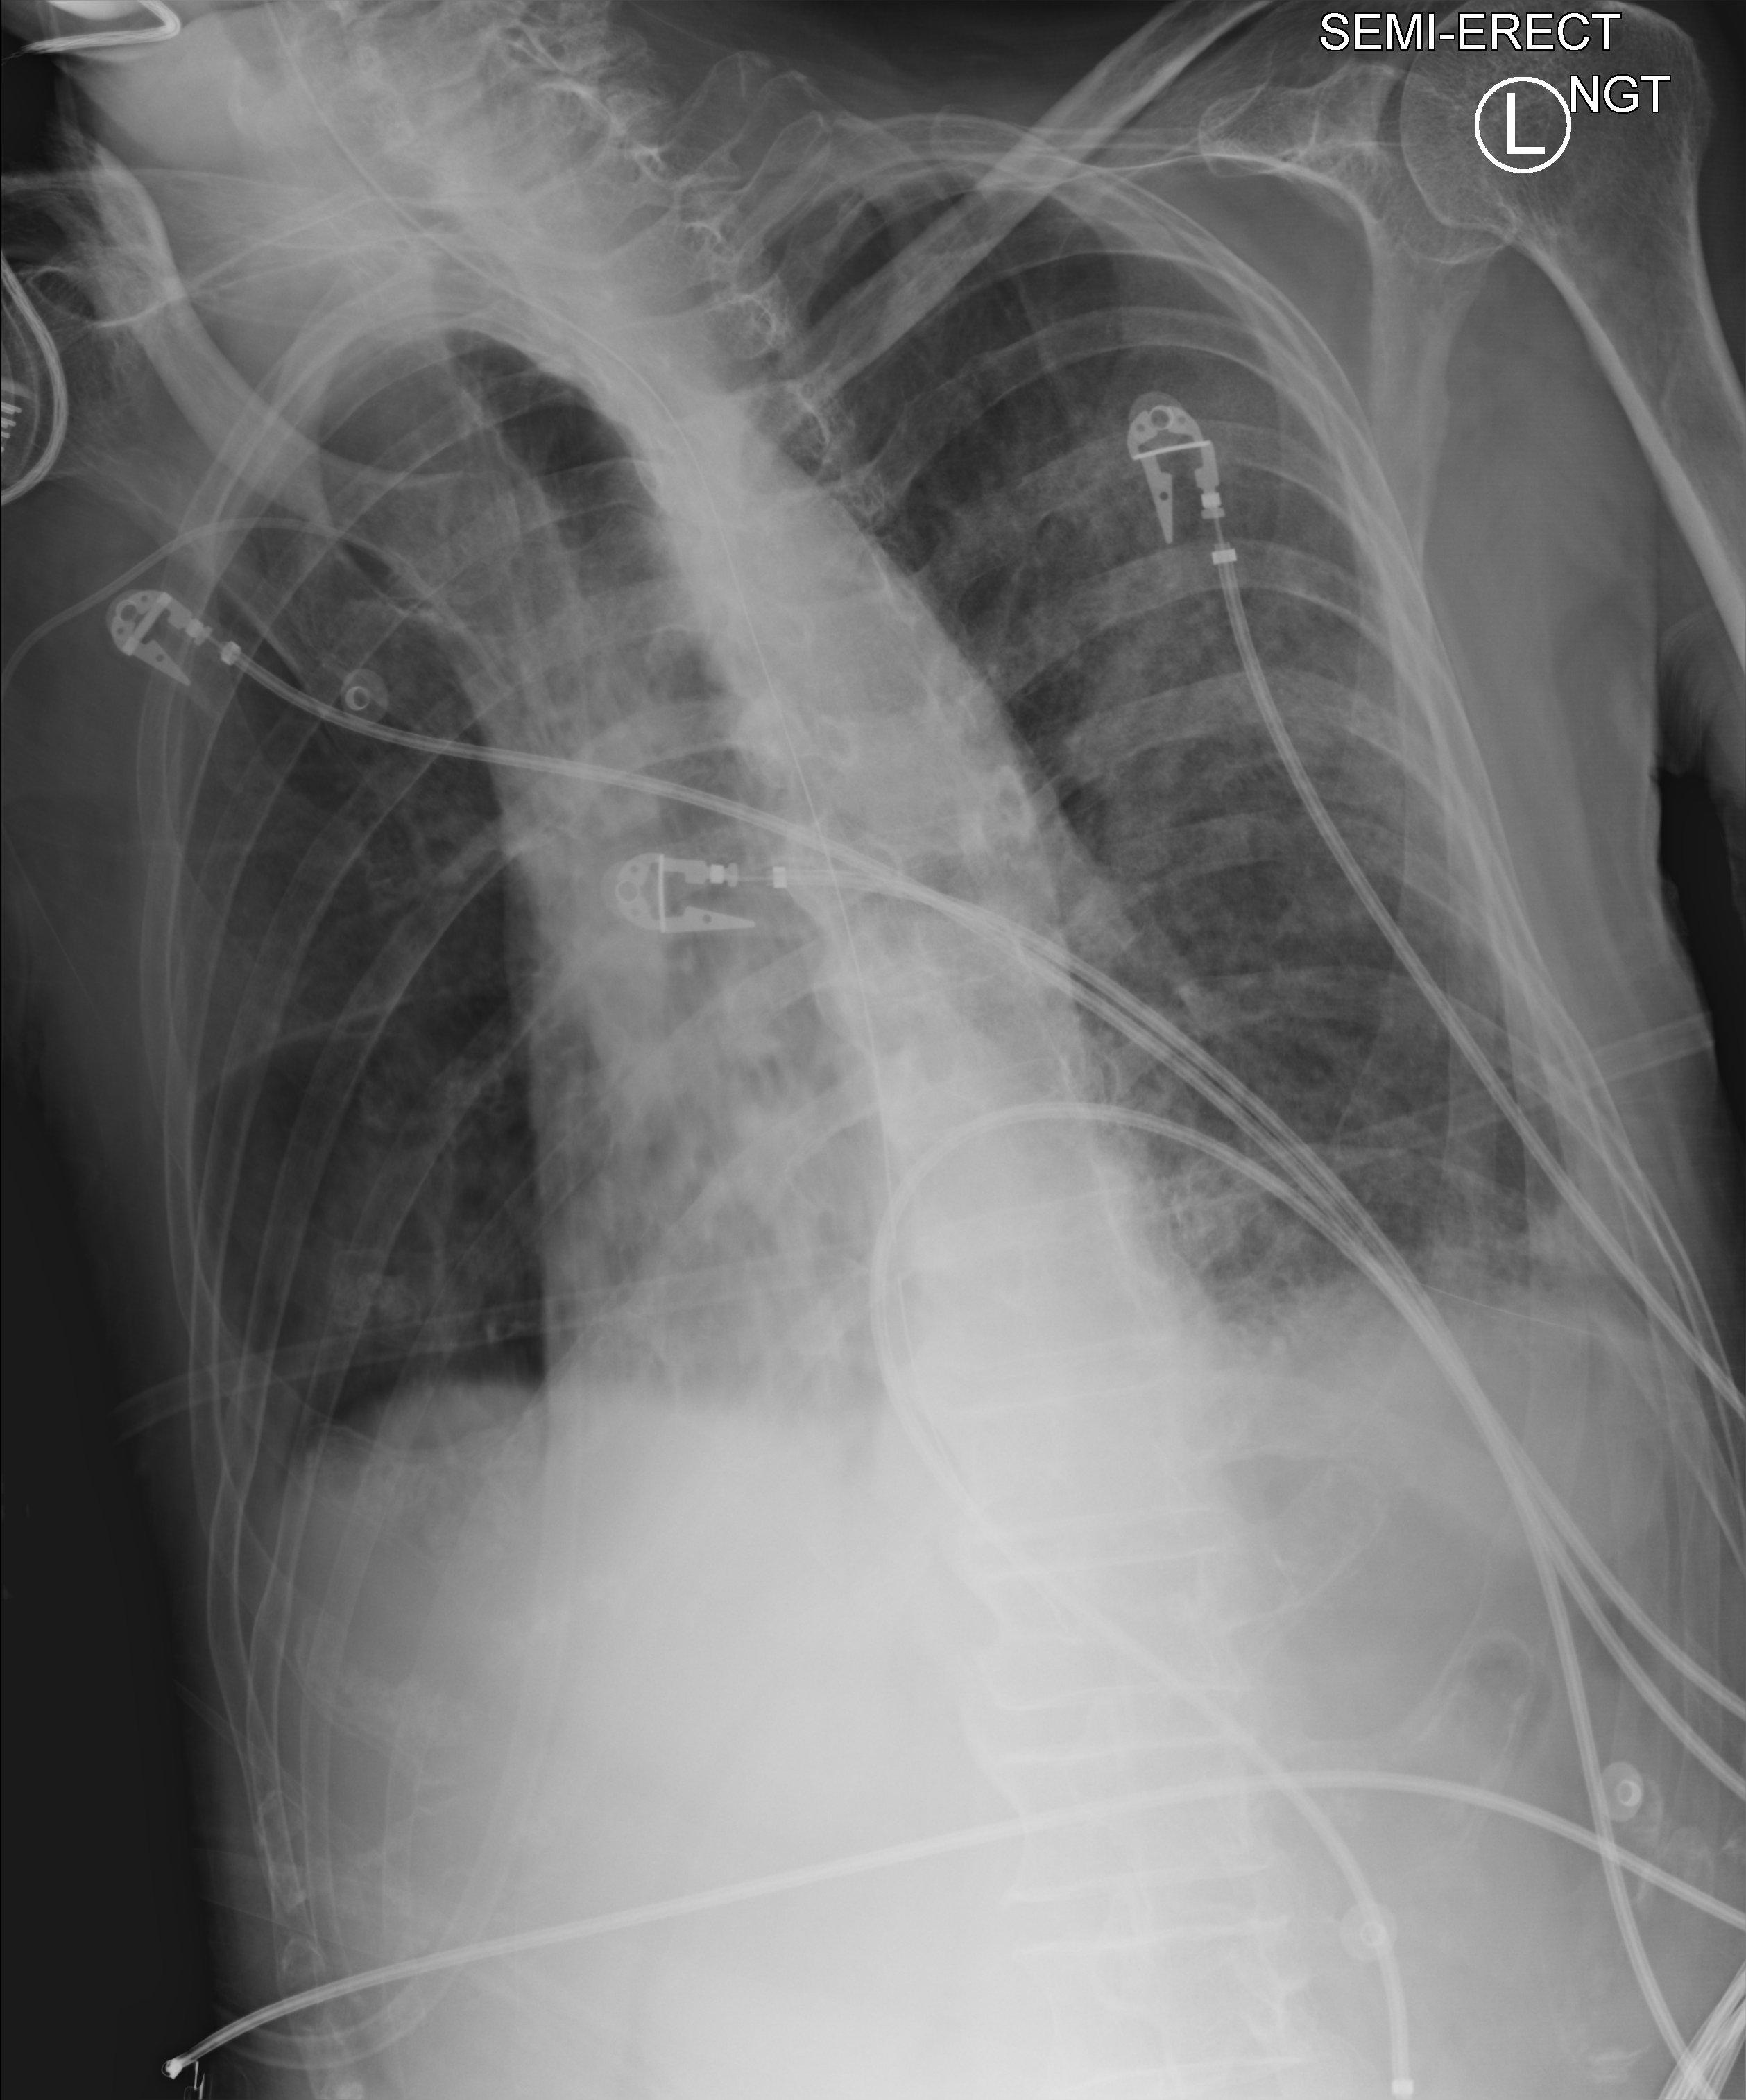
Frontal chest radiograph.
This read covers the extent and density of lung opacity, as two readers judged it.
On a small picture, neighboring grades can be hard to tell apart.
Right lung: ground-glass opacity, involving 25–75% (readers differ). Left lung: mixed opacity, mostly ground-glass, involving 51–75%.